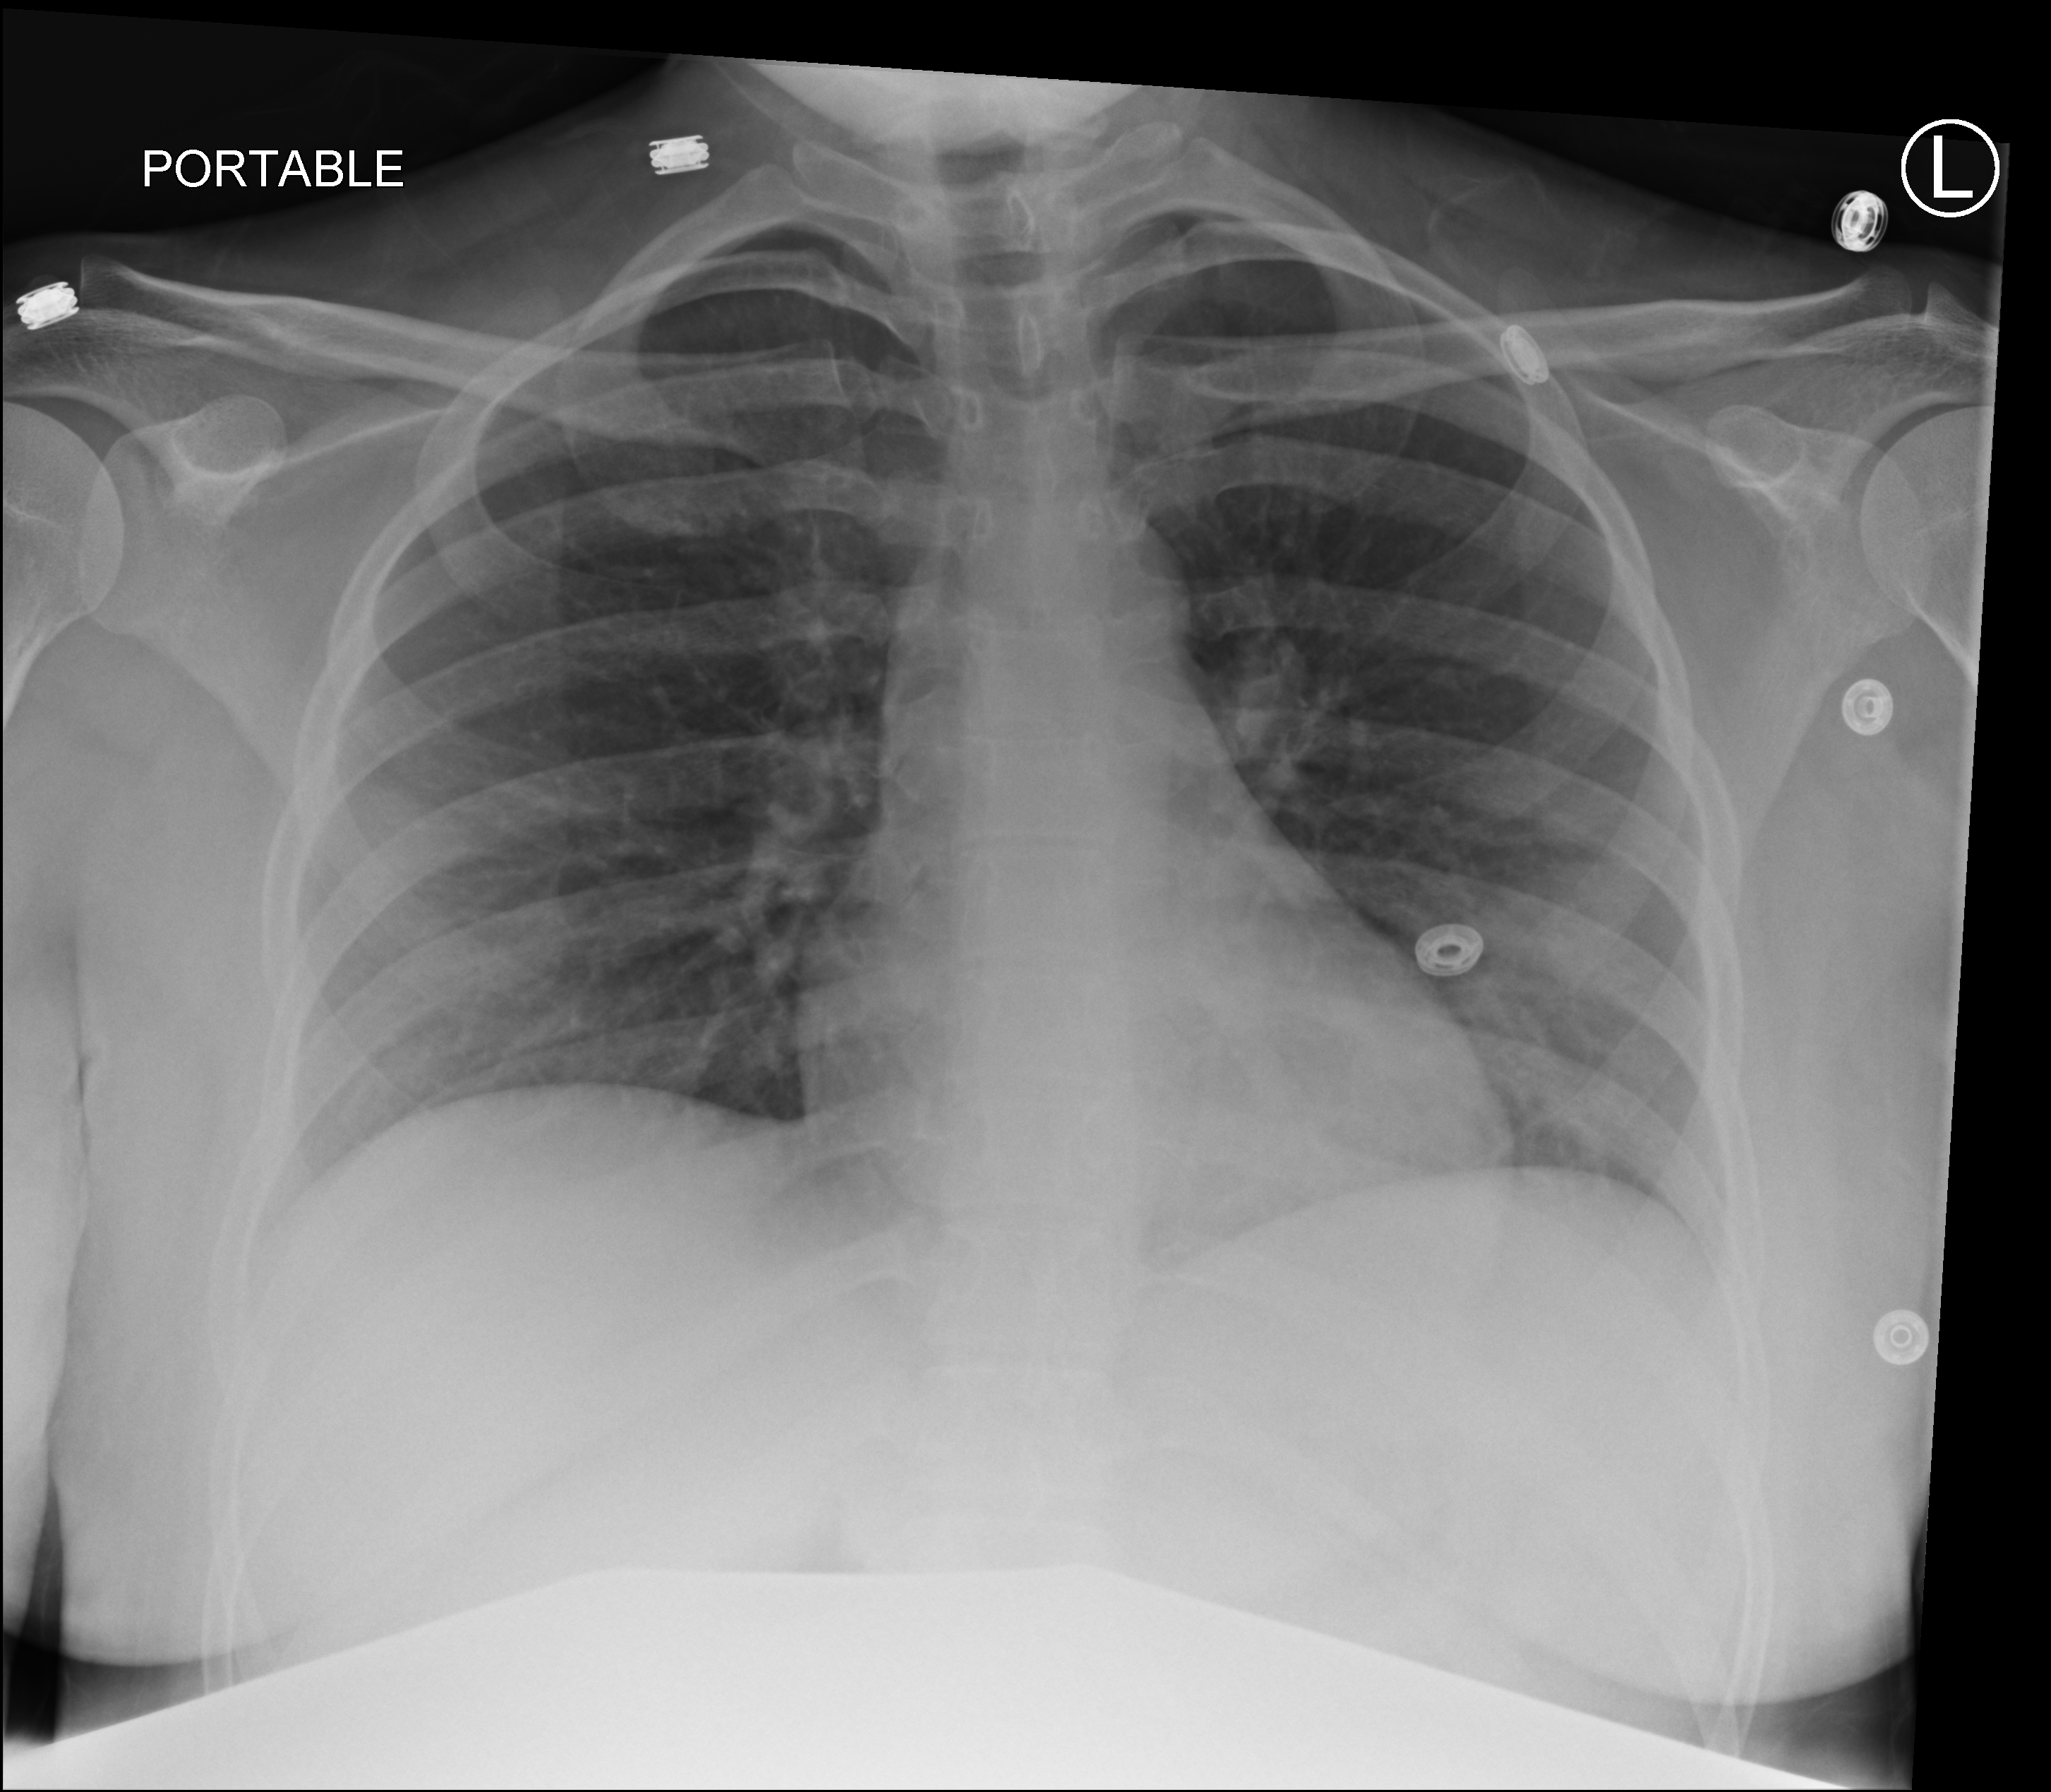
Frontal chest radiograph.
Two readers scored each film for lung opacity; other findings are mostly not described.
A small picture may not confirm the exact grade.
Right lung: ground-glass opacity, involving up to 50% (readers differ). Left lung: ground-glass opacity, involving up to 50% (readers differ).